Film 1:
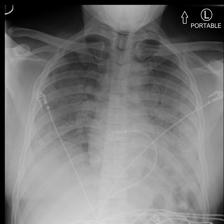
Chest X-ray, frontal view.
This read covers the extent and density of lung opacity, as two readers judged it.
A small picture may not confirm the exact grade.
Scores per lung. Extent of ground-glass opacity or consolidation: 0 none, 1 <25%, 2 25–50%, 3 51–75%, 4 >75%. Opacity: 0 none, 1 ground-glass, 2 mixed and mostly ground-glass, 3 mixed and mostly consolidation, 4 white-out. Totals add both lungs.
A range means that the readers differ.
Right lung extent 3, opacity 3; left lung extent 3, opacity 3. Mean totals: extent 6 of 8, opacity 6 of 8.
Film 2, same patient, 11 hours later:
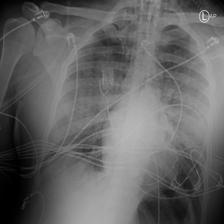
Right lung extent 3–4, opacity 3; left lung extent 3–4, opacity 3. Mean totals: extent 7 of 8, opacity 6 of 8.
From the first film to the last, mean total extent rose from 6 to 7 of 8.